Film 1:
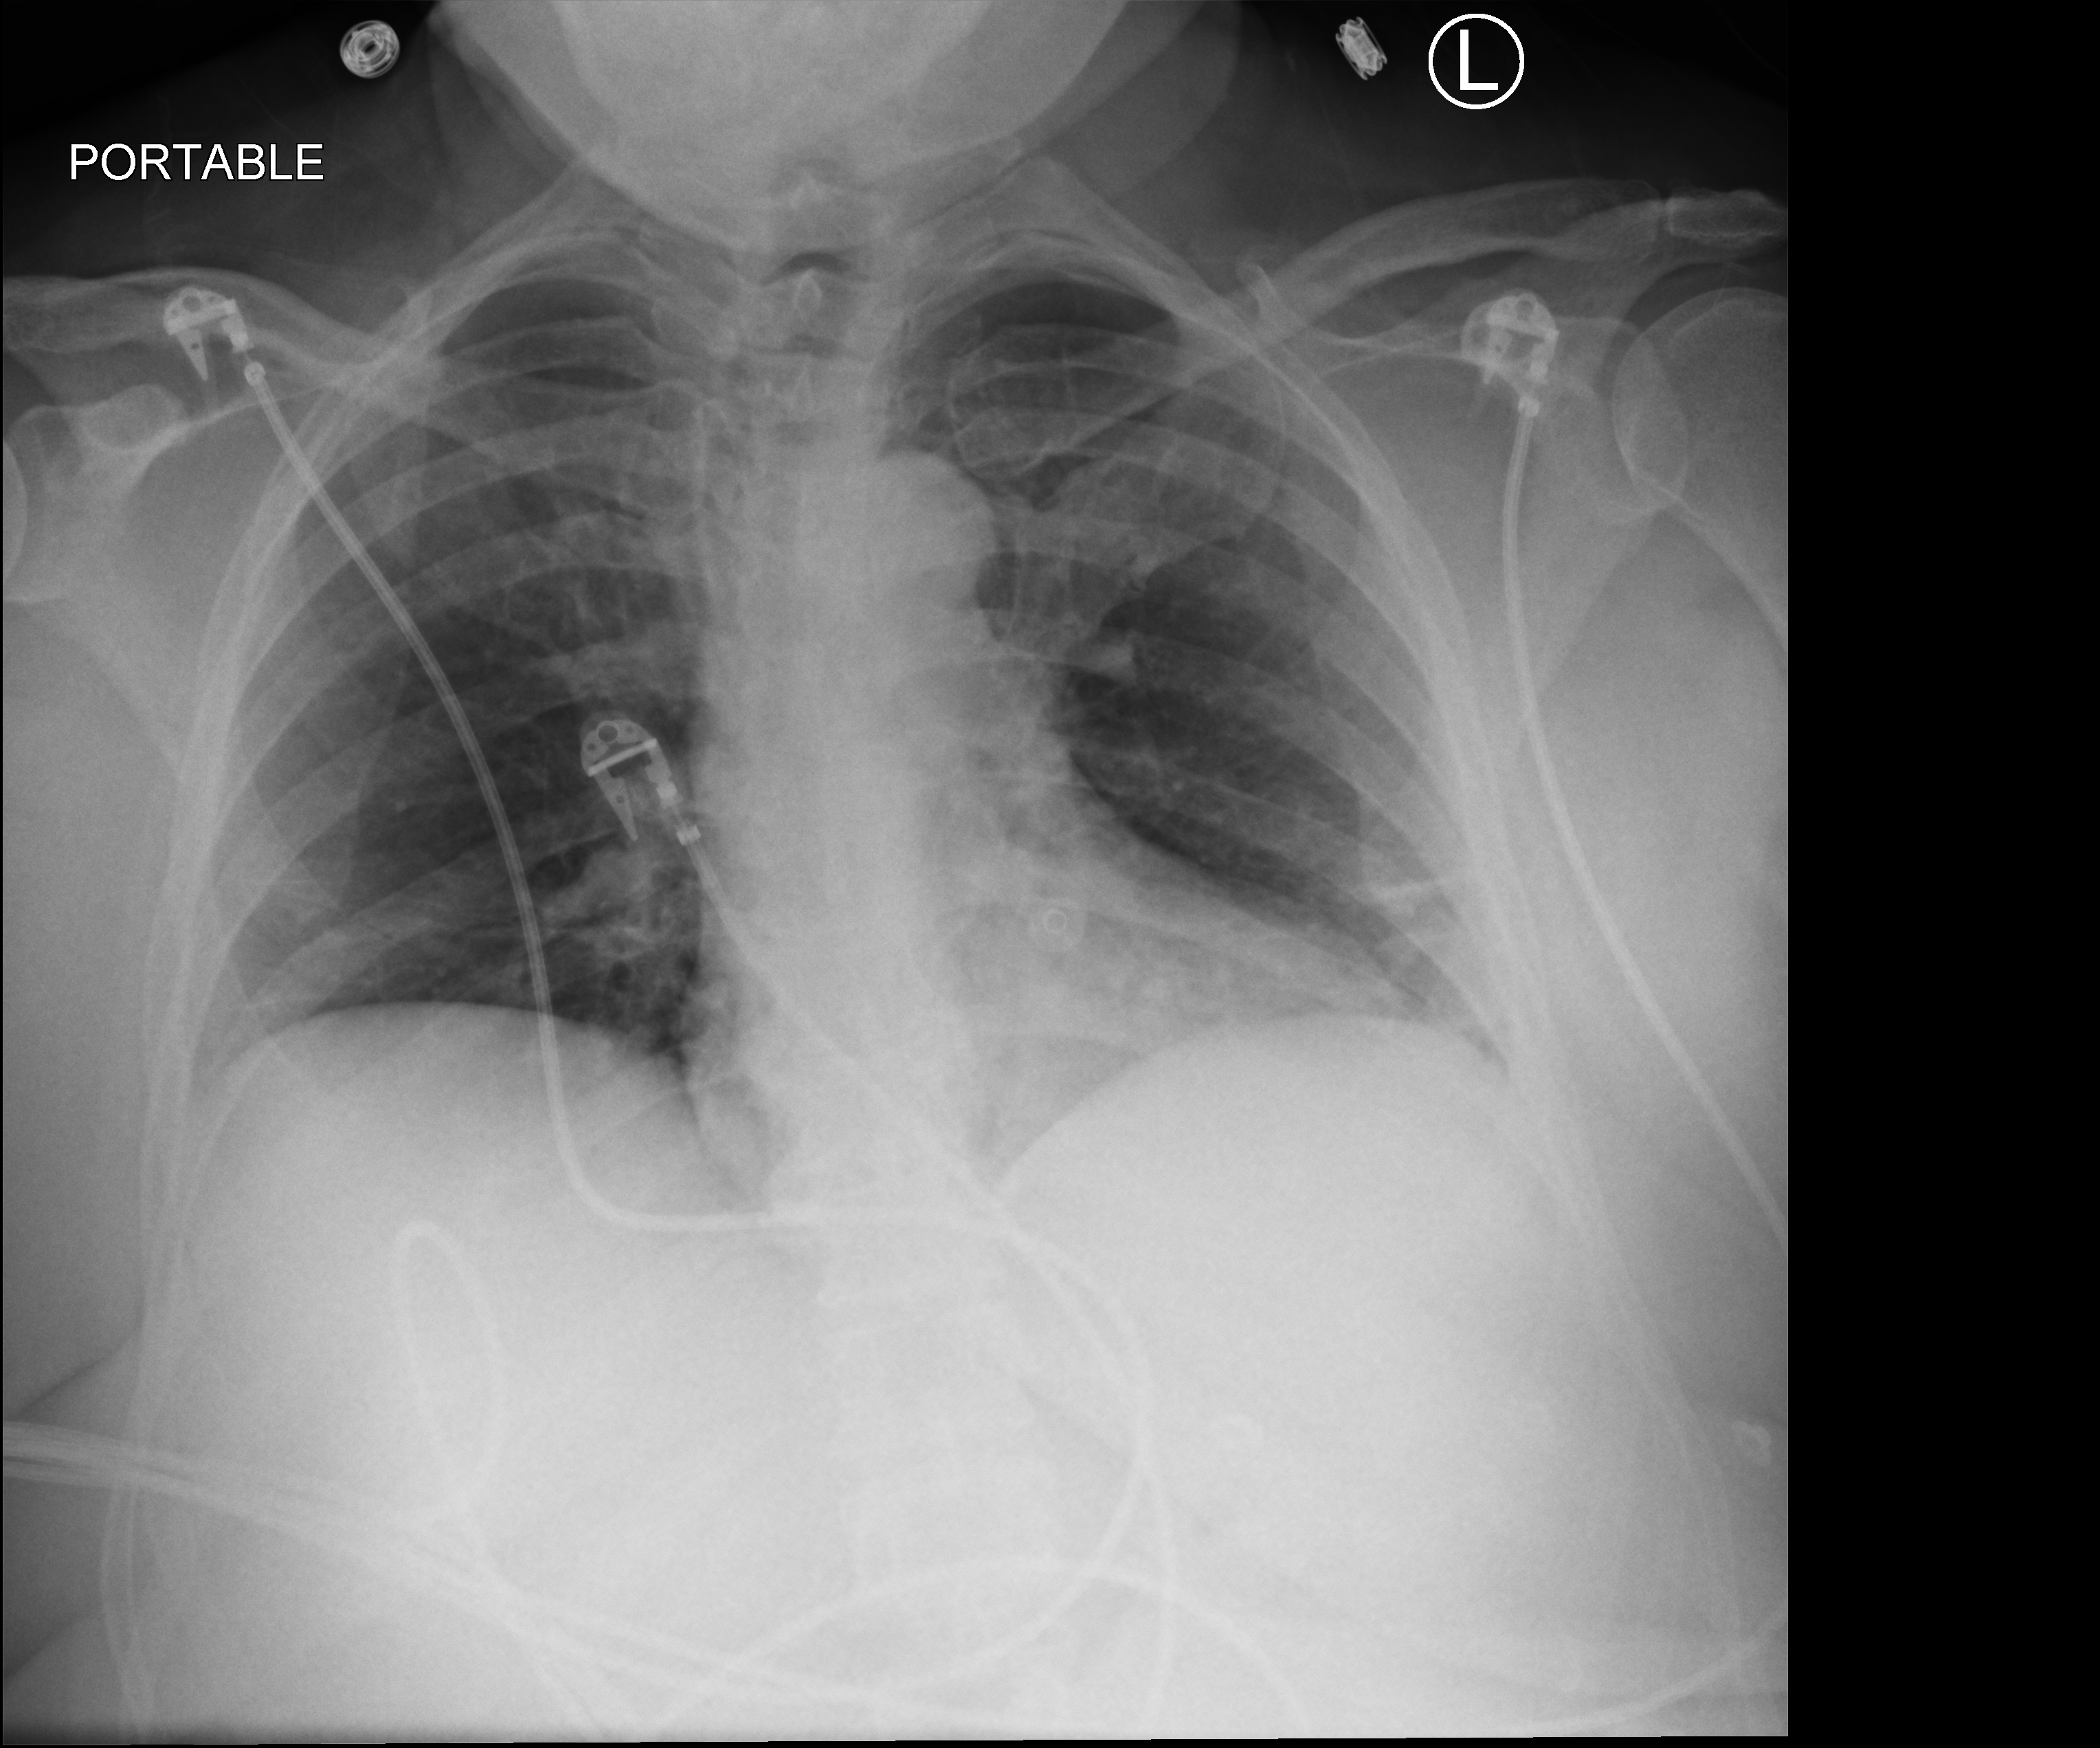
Frontal chest film.
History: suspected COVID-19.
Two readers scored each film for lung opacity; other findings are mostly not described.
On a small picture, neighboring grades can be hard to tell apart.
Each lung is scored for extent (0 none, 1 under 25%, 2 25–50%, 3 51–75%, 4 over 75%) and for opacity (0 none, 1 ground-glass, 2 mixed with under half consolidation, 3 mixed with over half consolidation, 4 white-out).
{"reads": [{"right_extent": 0, "right_opacity": 0, "left_extent": 1, "left_opacity": 2}, {"right_extent": 1, "right_opacity": 1, "left_extent": 1, "left_opacity": 1}]}
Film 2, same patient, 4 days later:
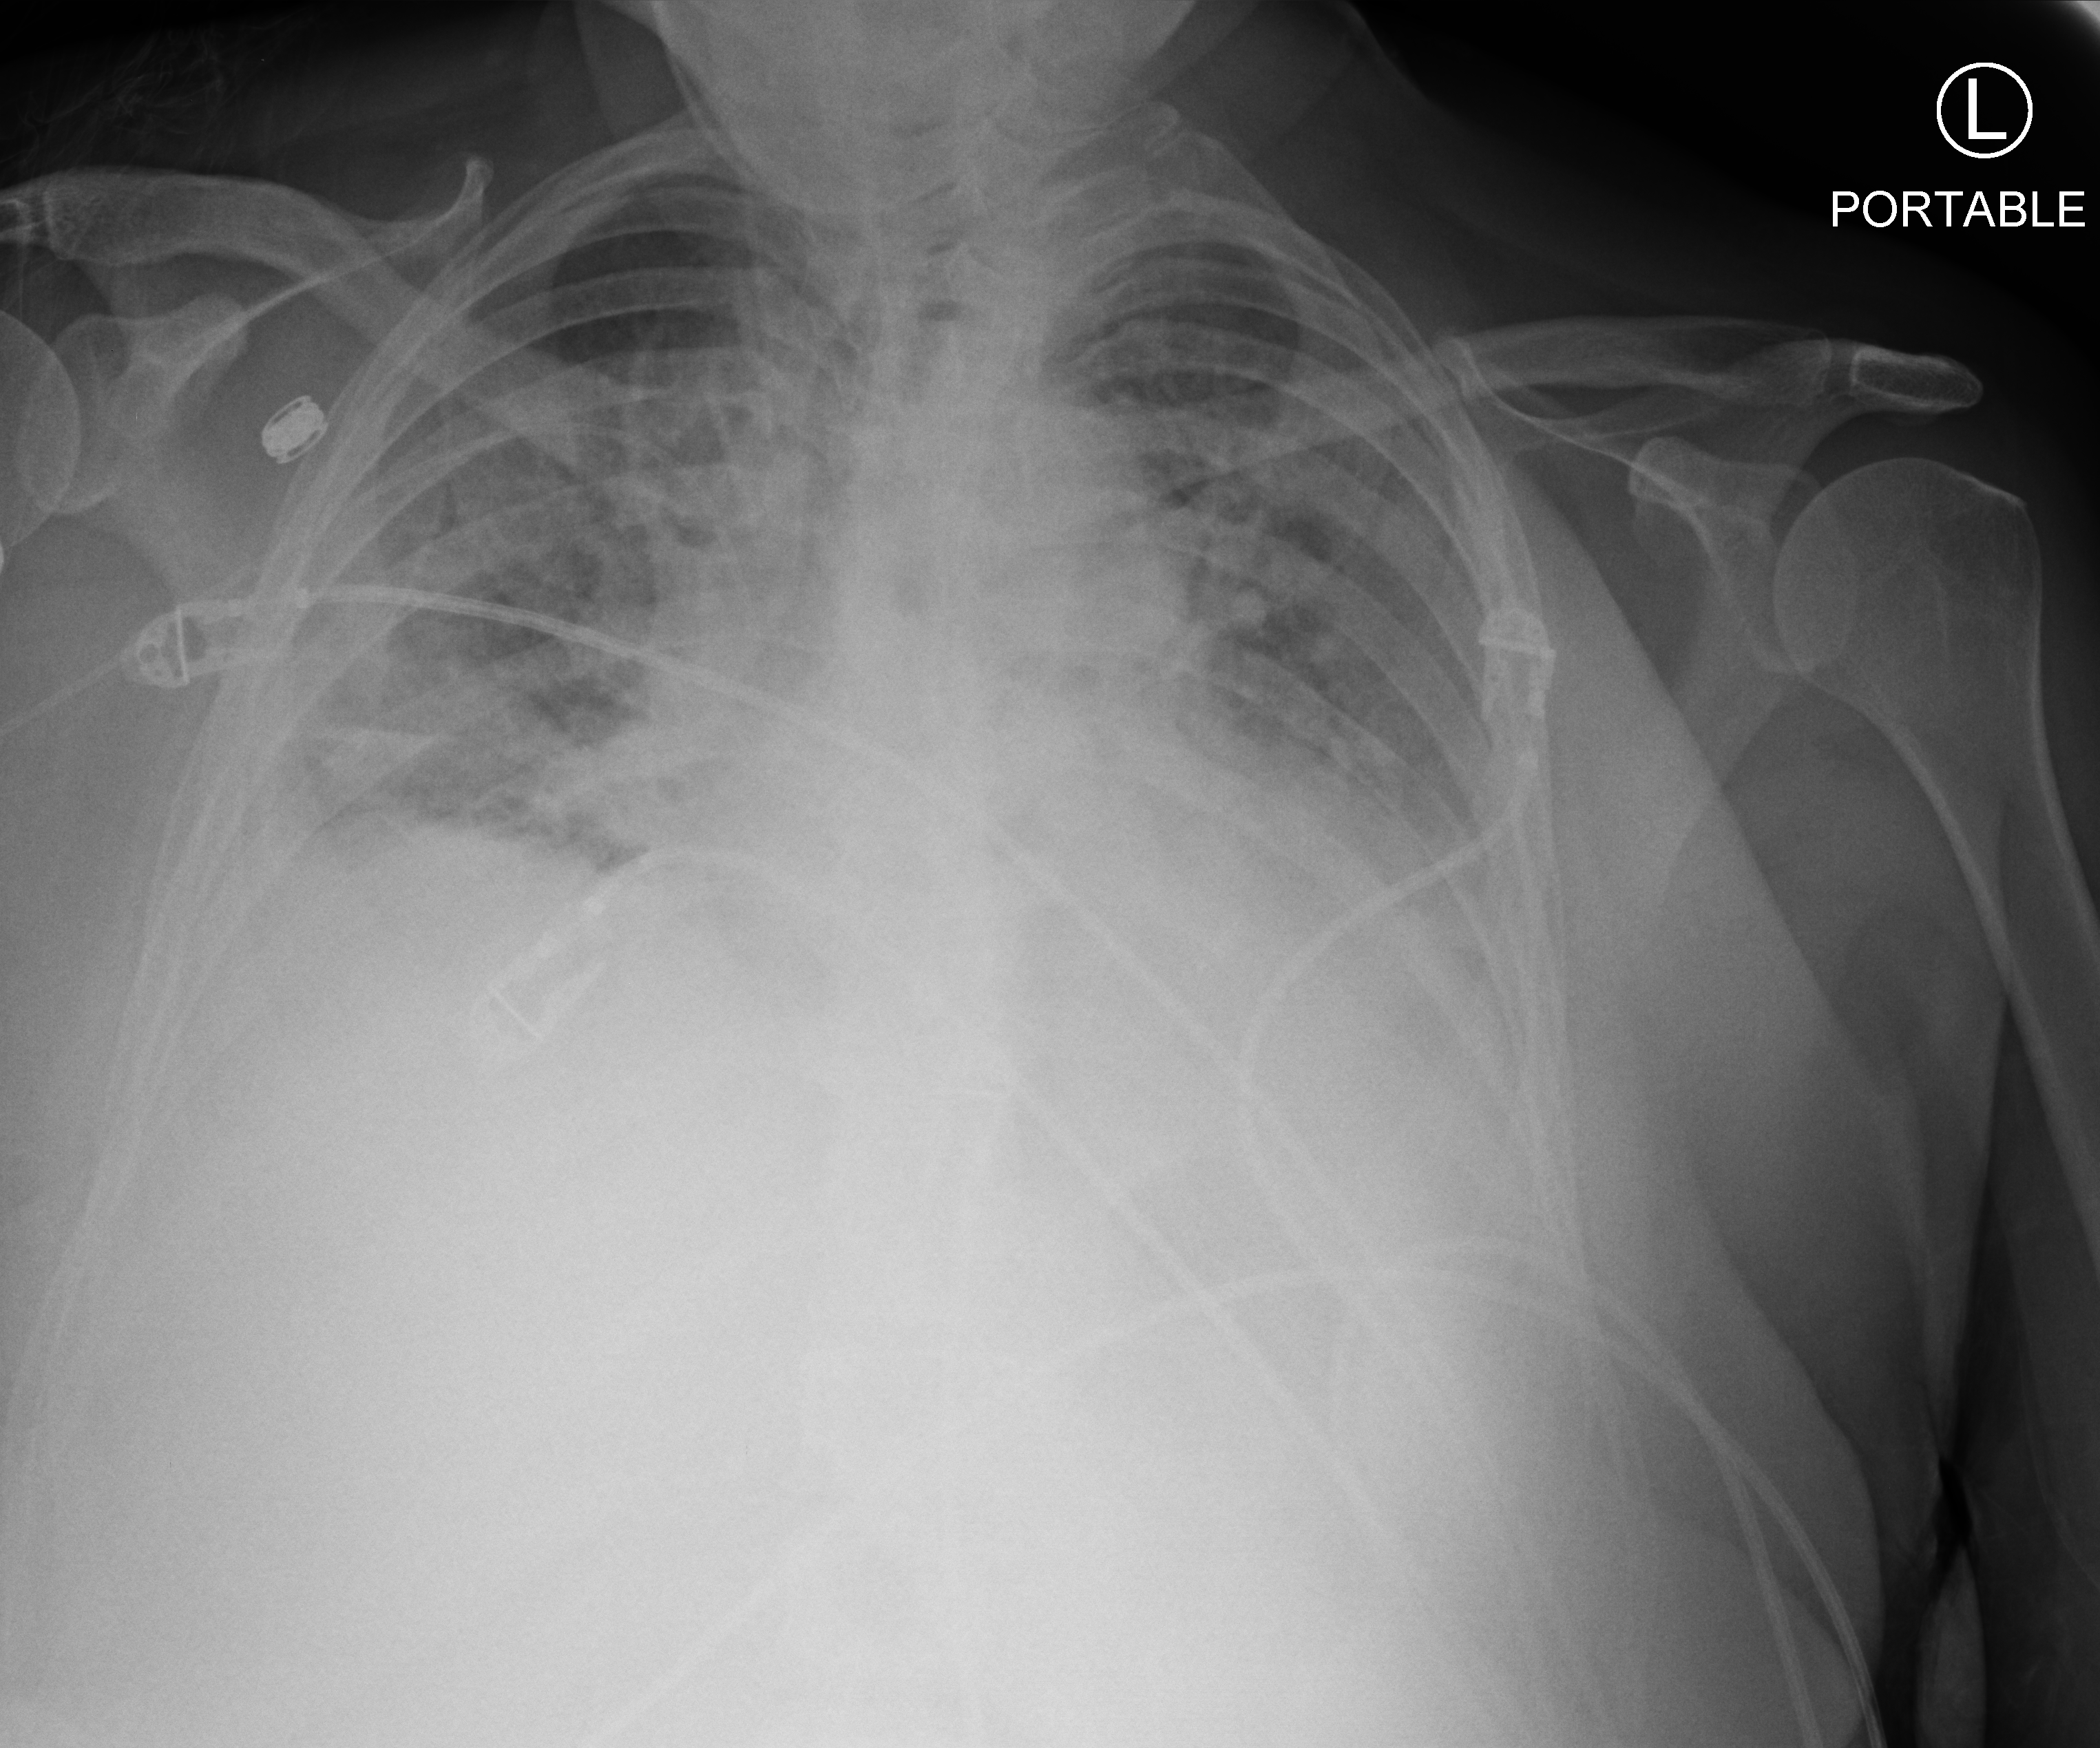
{"reads": [{"right_extent": 3, "right_opacity": 2, "left_extent": 3, "left_opacity": 2}, {"right_extent": 3, "right_opacity": 3, "left_extent": 3, "left_opacity": 3}]}
Mean total extent rose from 1.5 of 8 on the first film to 6 on the last.